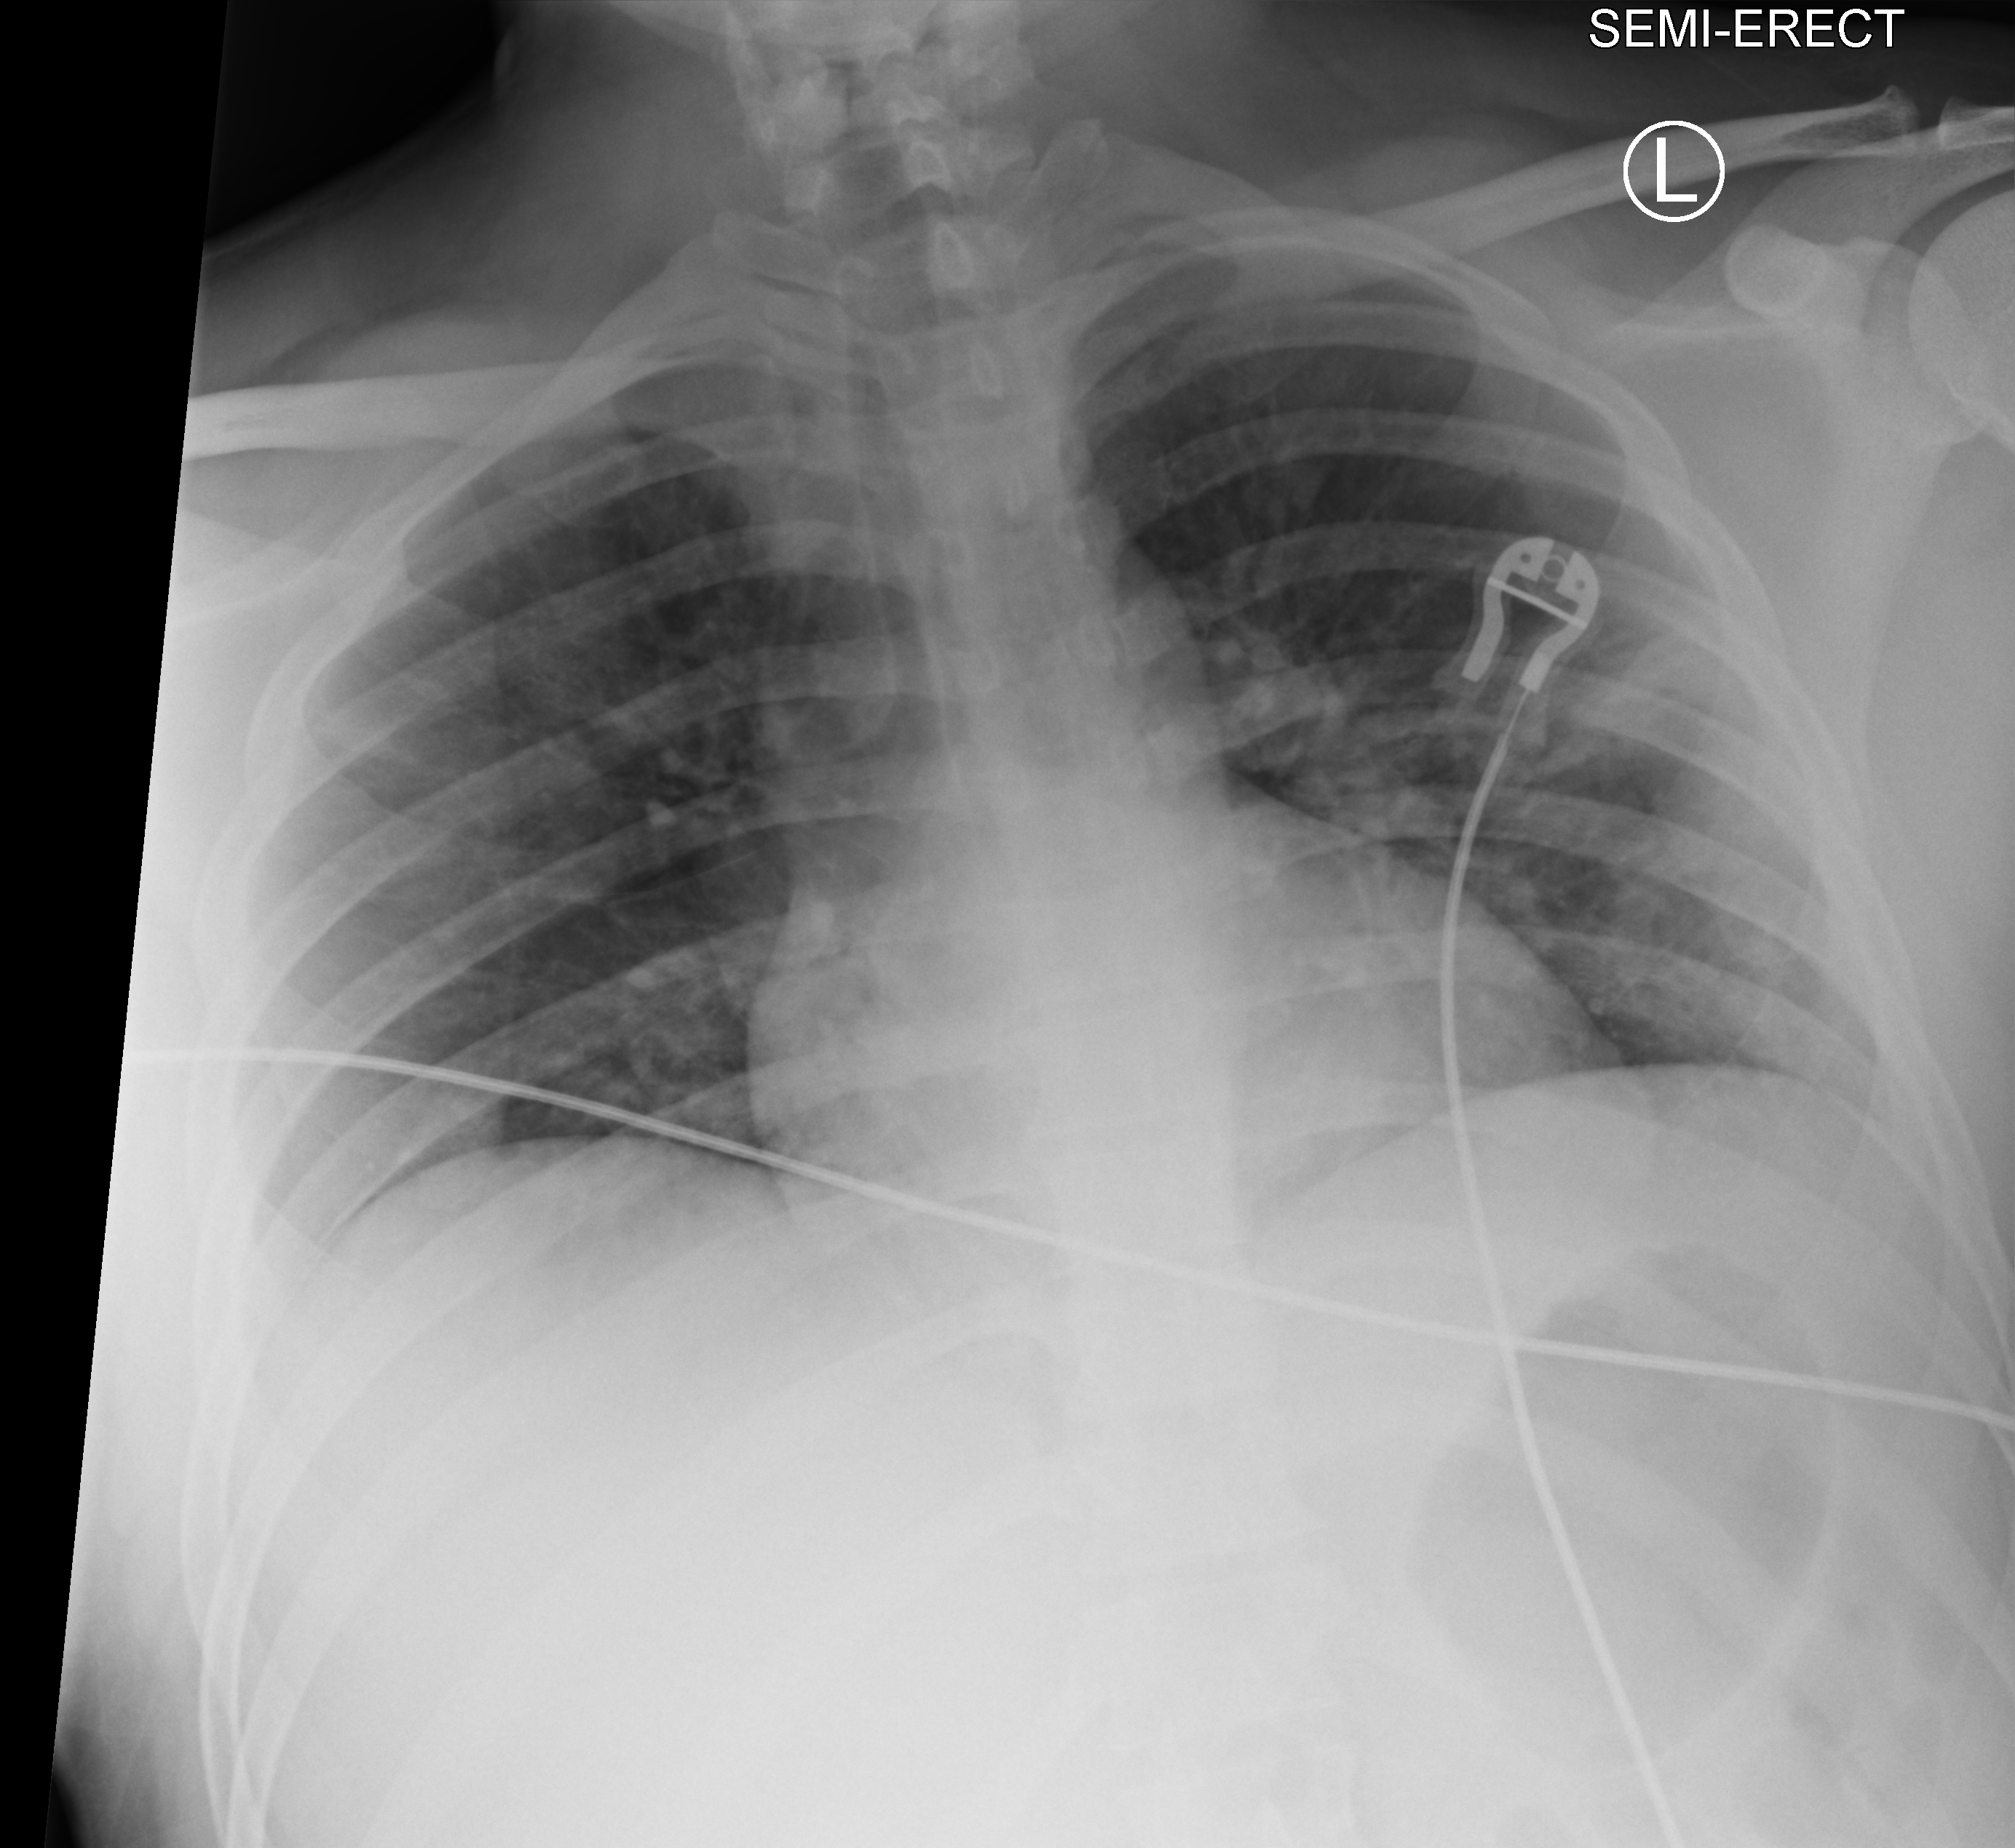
Chest X-ray, frontal view.
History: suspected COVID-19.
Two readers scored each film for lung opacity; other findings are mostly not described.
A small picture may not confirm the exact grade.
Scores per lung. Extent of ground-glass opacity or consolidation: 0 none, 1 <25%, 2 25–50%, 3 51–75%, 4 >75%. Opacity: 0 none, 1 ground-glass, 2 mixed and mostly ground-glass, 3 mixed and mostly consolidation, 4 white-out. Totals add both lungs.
Reader 1: extent right 0, left 2 (total 2); opacity right 0, left 3 (total 3).
Reader 2: extent right 0, left 2 (total 2); opacity right 0, left 1 (total 1).